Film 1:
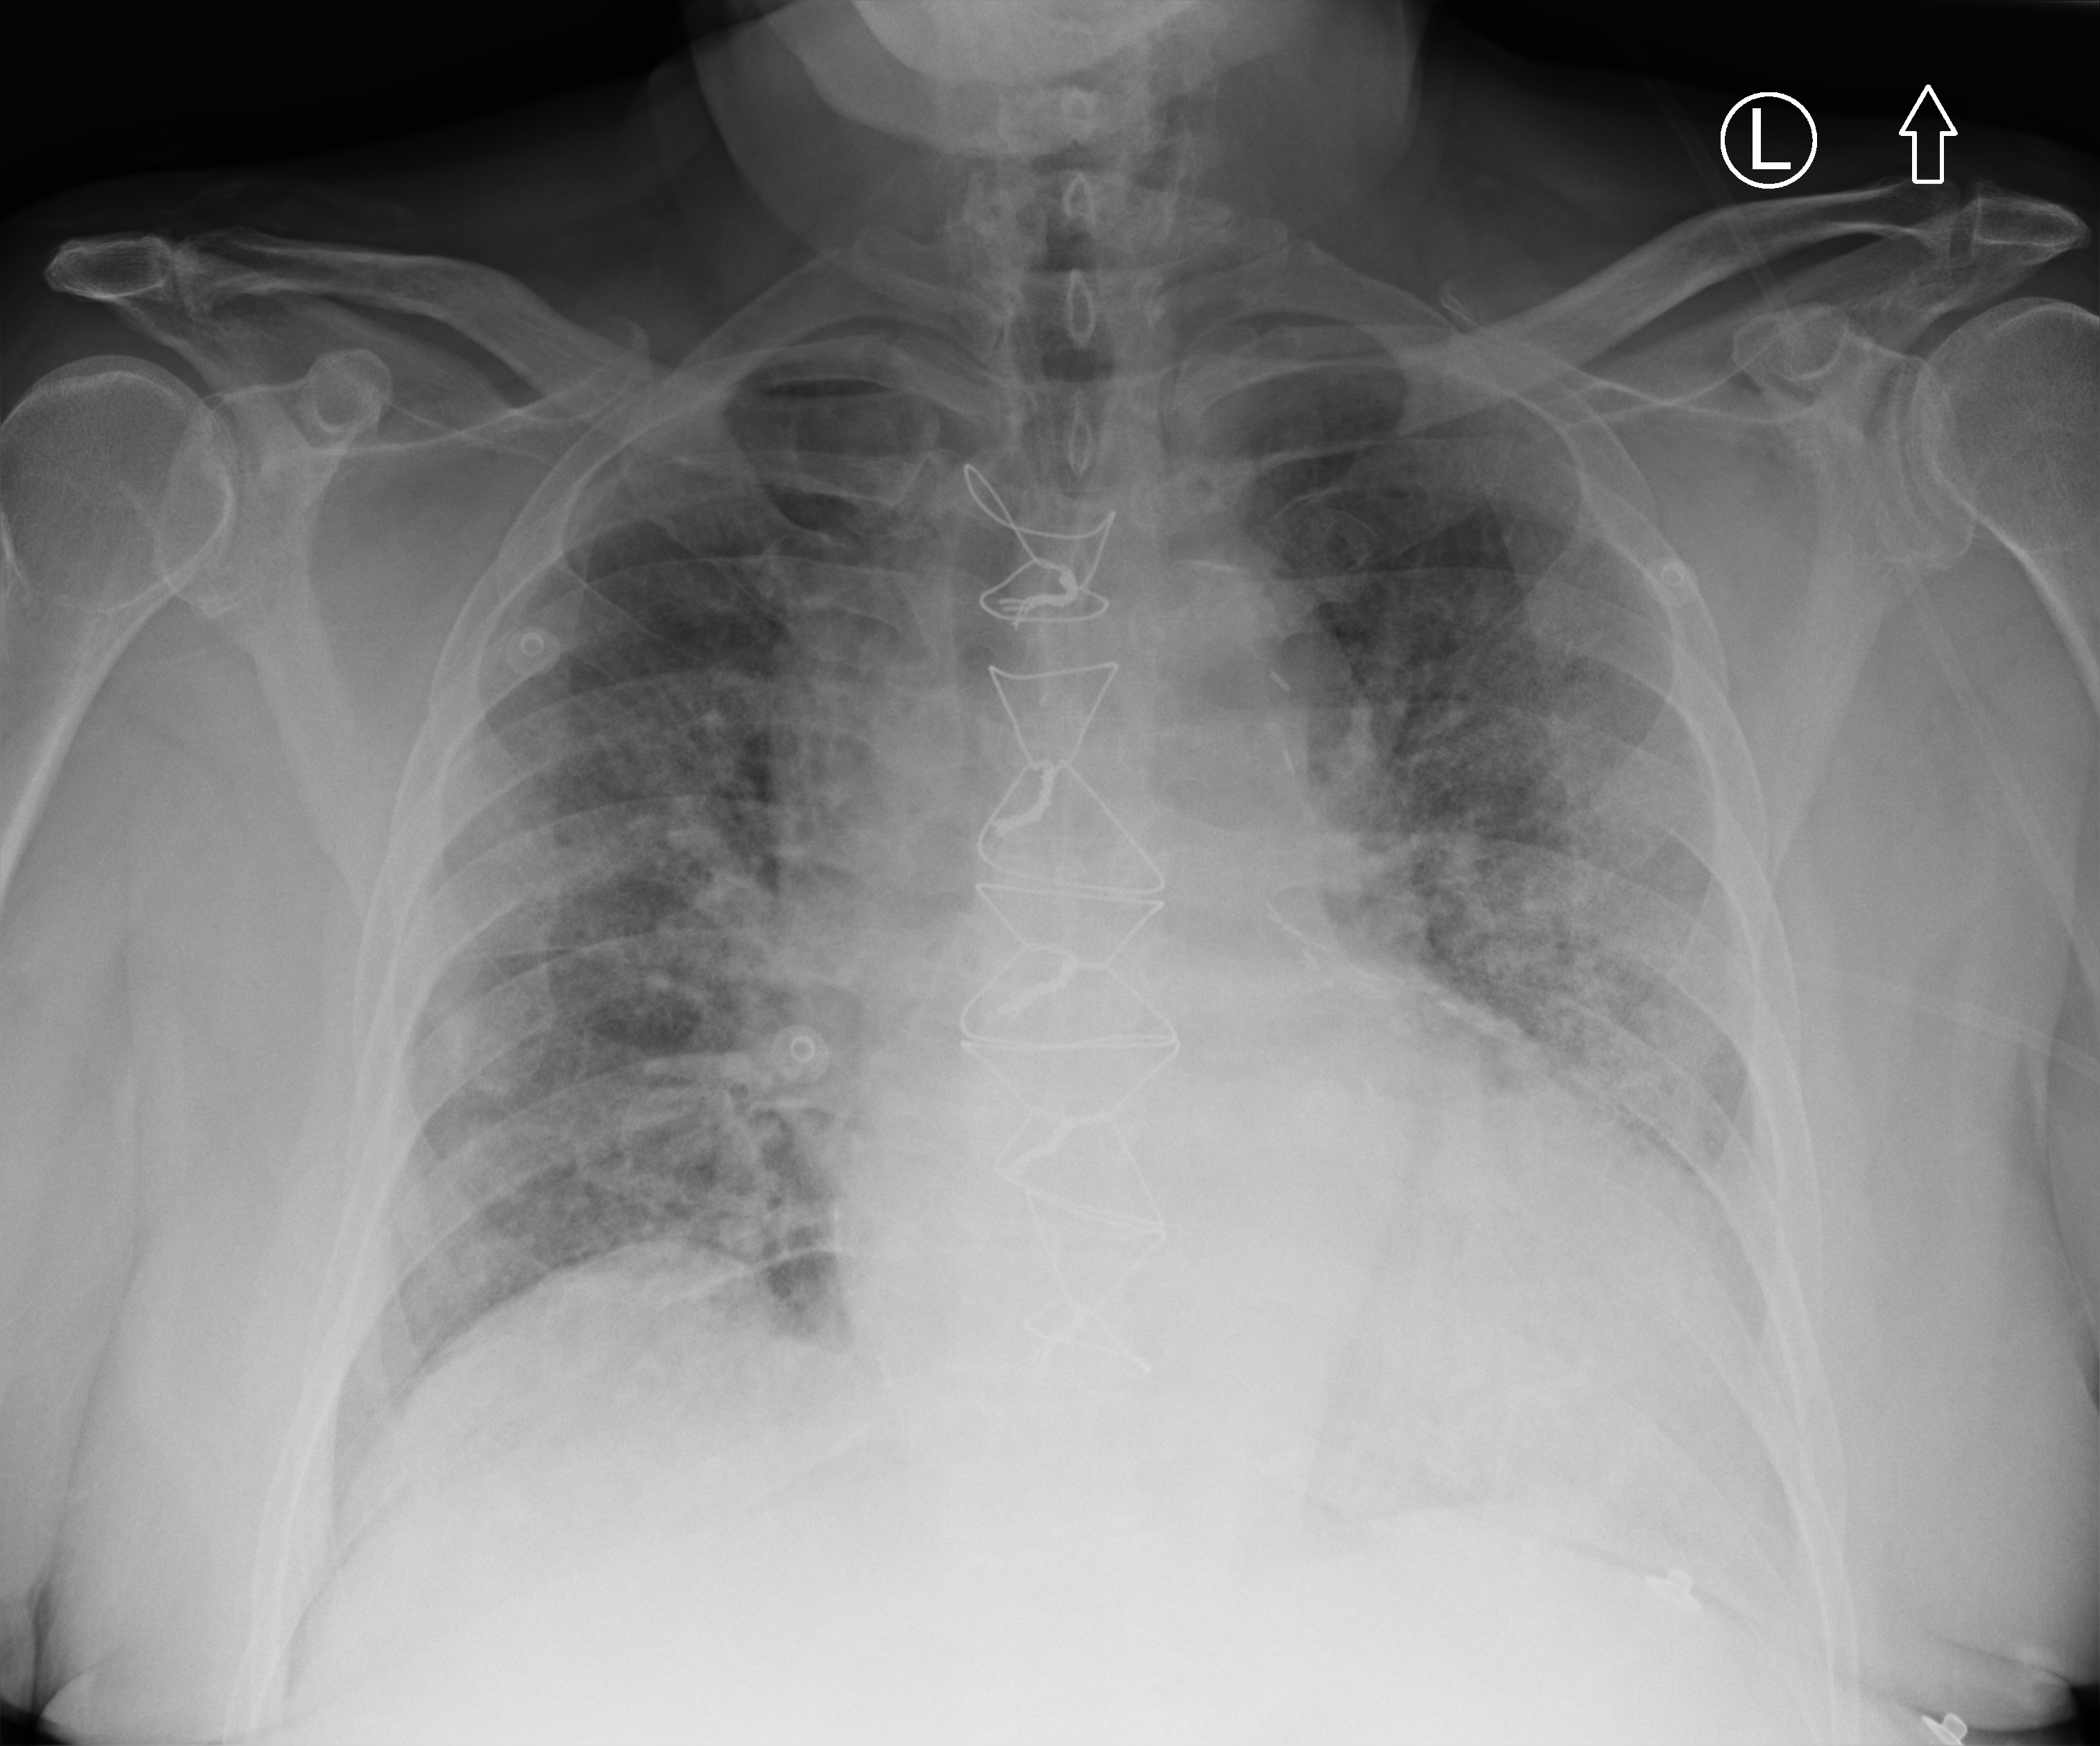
Frontal chest film.
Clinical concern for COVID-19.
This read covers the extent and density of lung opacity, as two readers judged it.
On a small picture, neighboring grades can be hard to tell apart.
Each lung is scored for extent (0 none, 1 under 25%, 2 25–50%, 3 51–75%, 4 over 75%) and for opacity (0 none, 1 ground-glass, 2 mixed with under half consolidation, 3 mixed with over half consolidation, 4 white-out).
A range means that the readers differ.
Right lung extent 3–4, opacity 1; left lung extent 3–4, opacity 1. Mean totals: extent 7 of 8, opacity 2 of 8.
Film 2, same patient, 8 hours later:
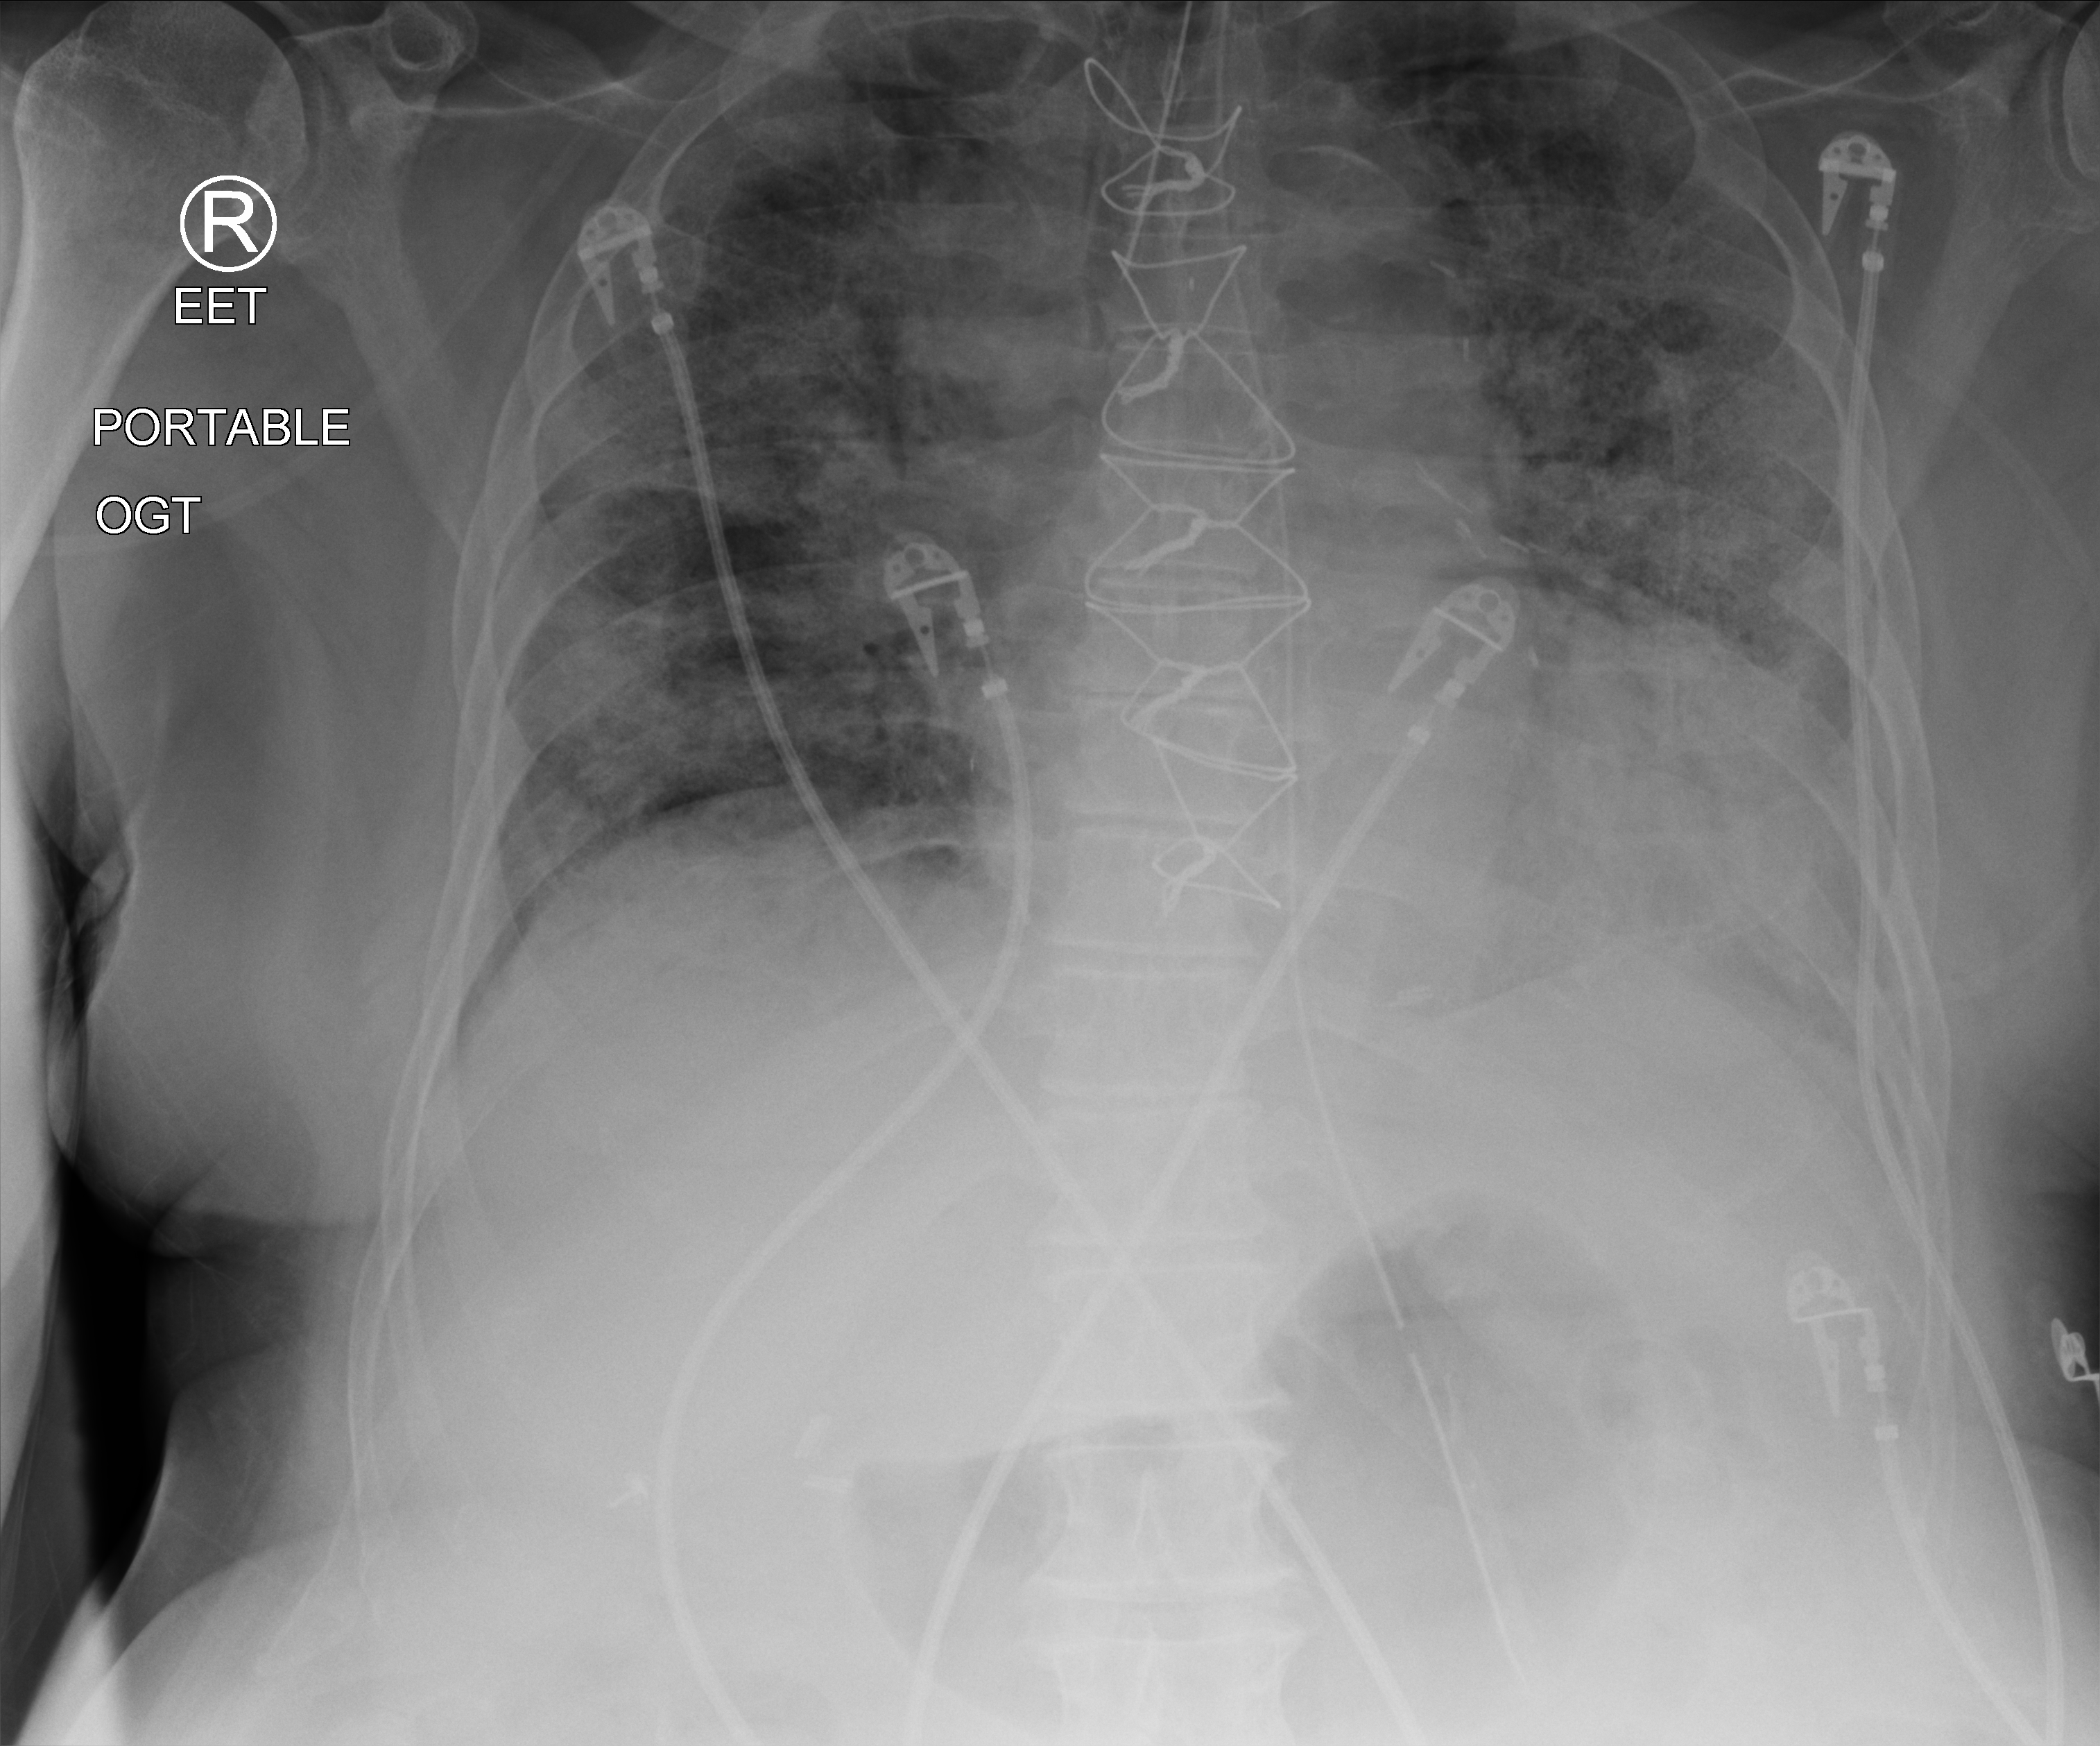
Right lung extent 4, opacity 2; left lung extent 4, opacity 2. Mean totals: extent 8 of 8, opacity 4 of 8.
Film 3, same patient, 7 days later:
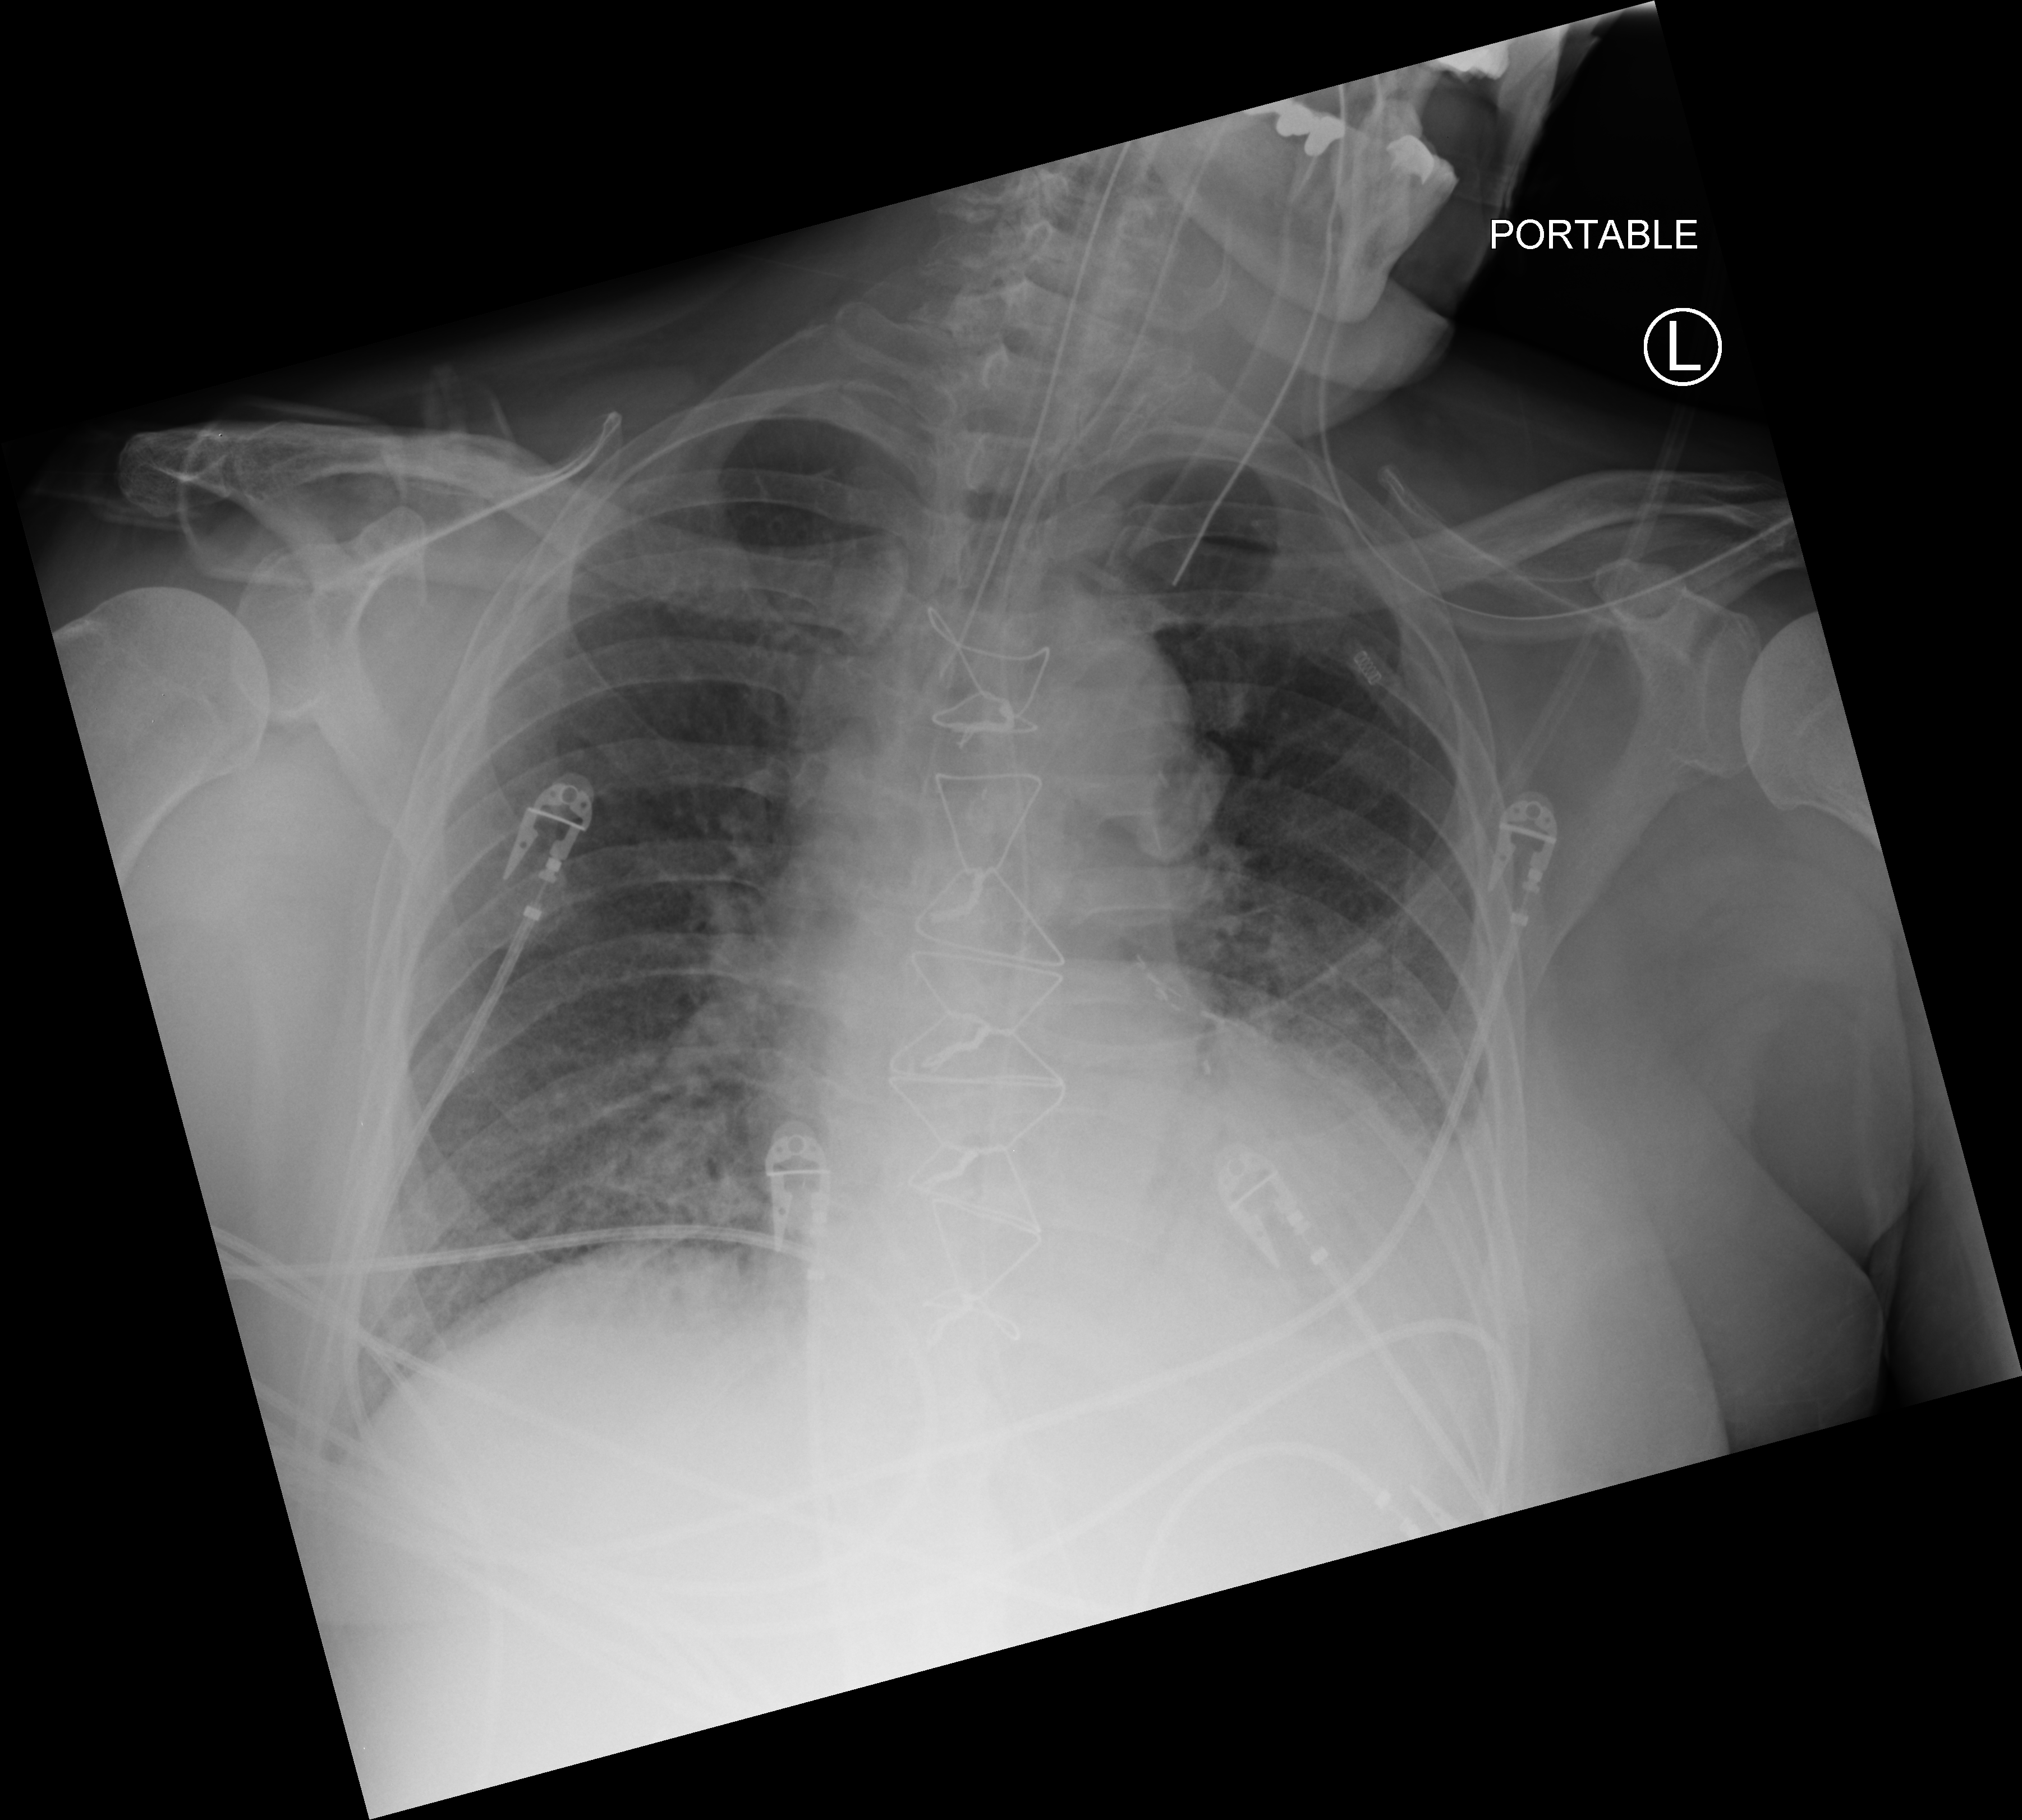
Right lung extent 1, opacity 1; left lung extent 1–2, opacity 2. Mean totals: extent 2.5 of 8, opacity 3 of 8.
Mean total extent fell from 7 of 8 on the first film to 2.5 on the last.